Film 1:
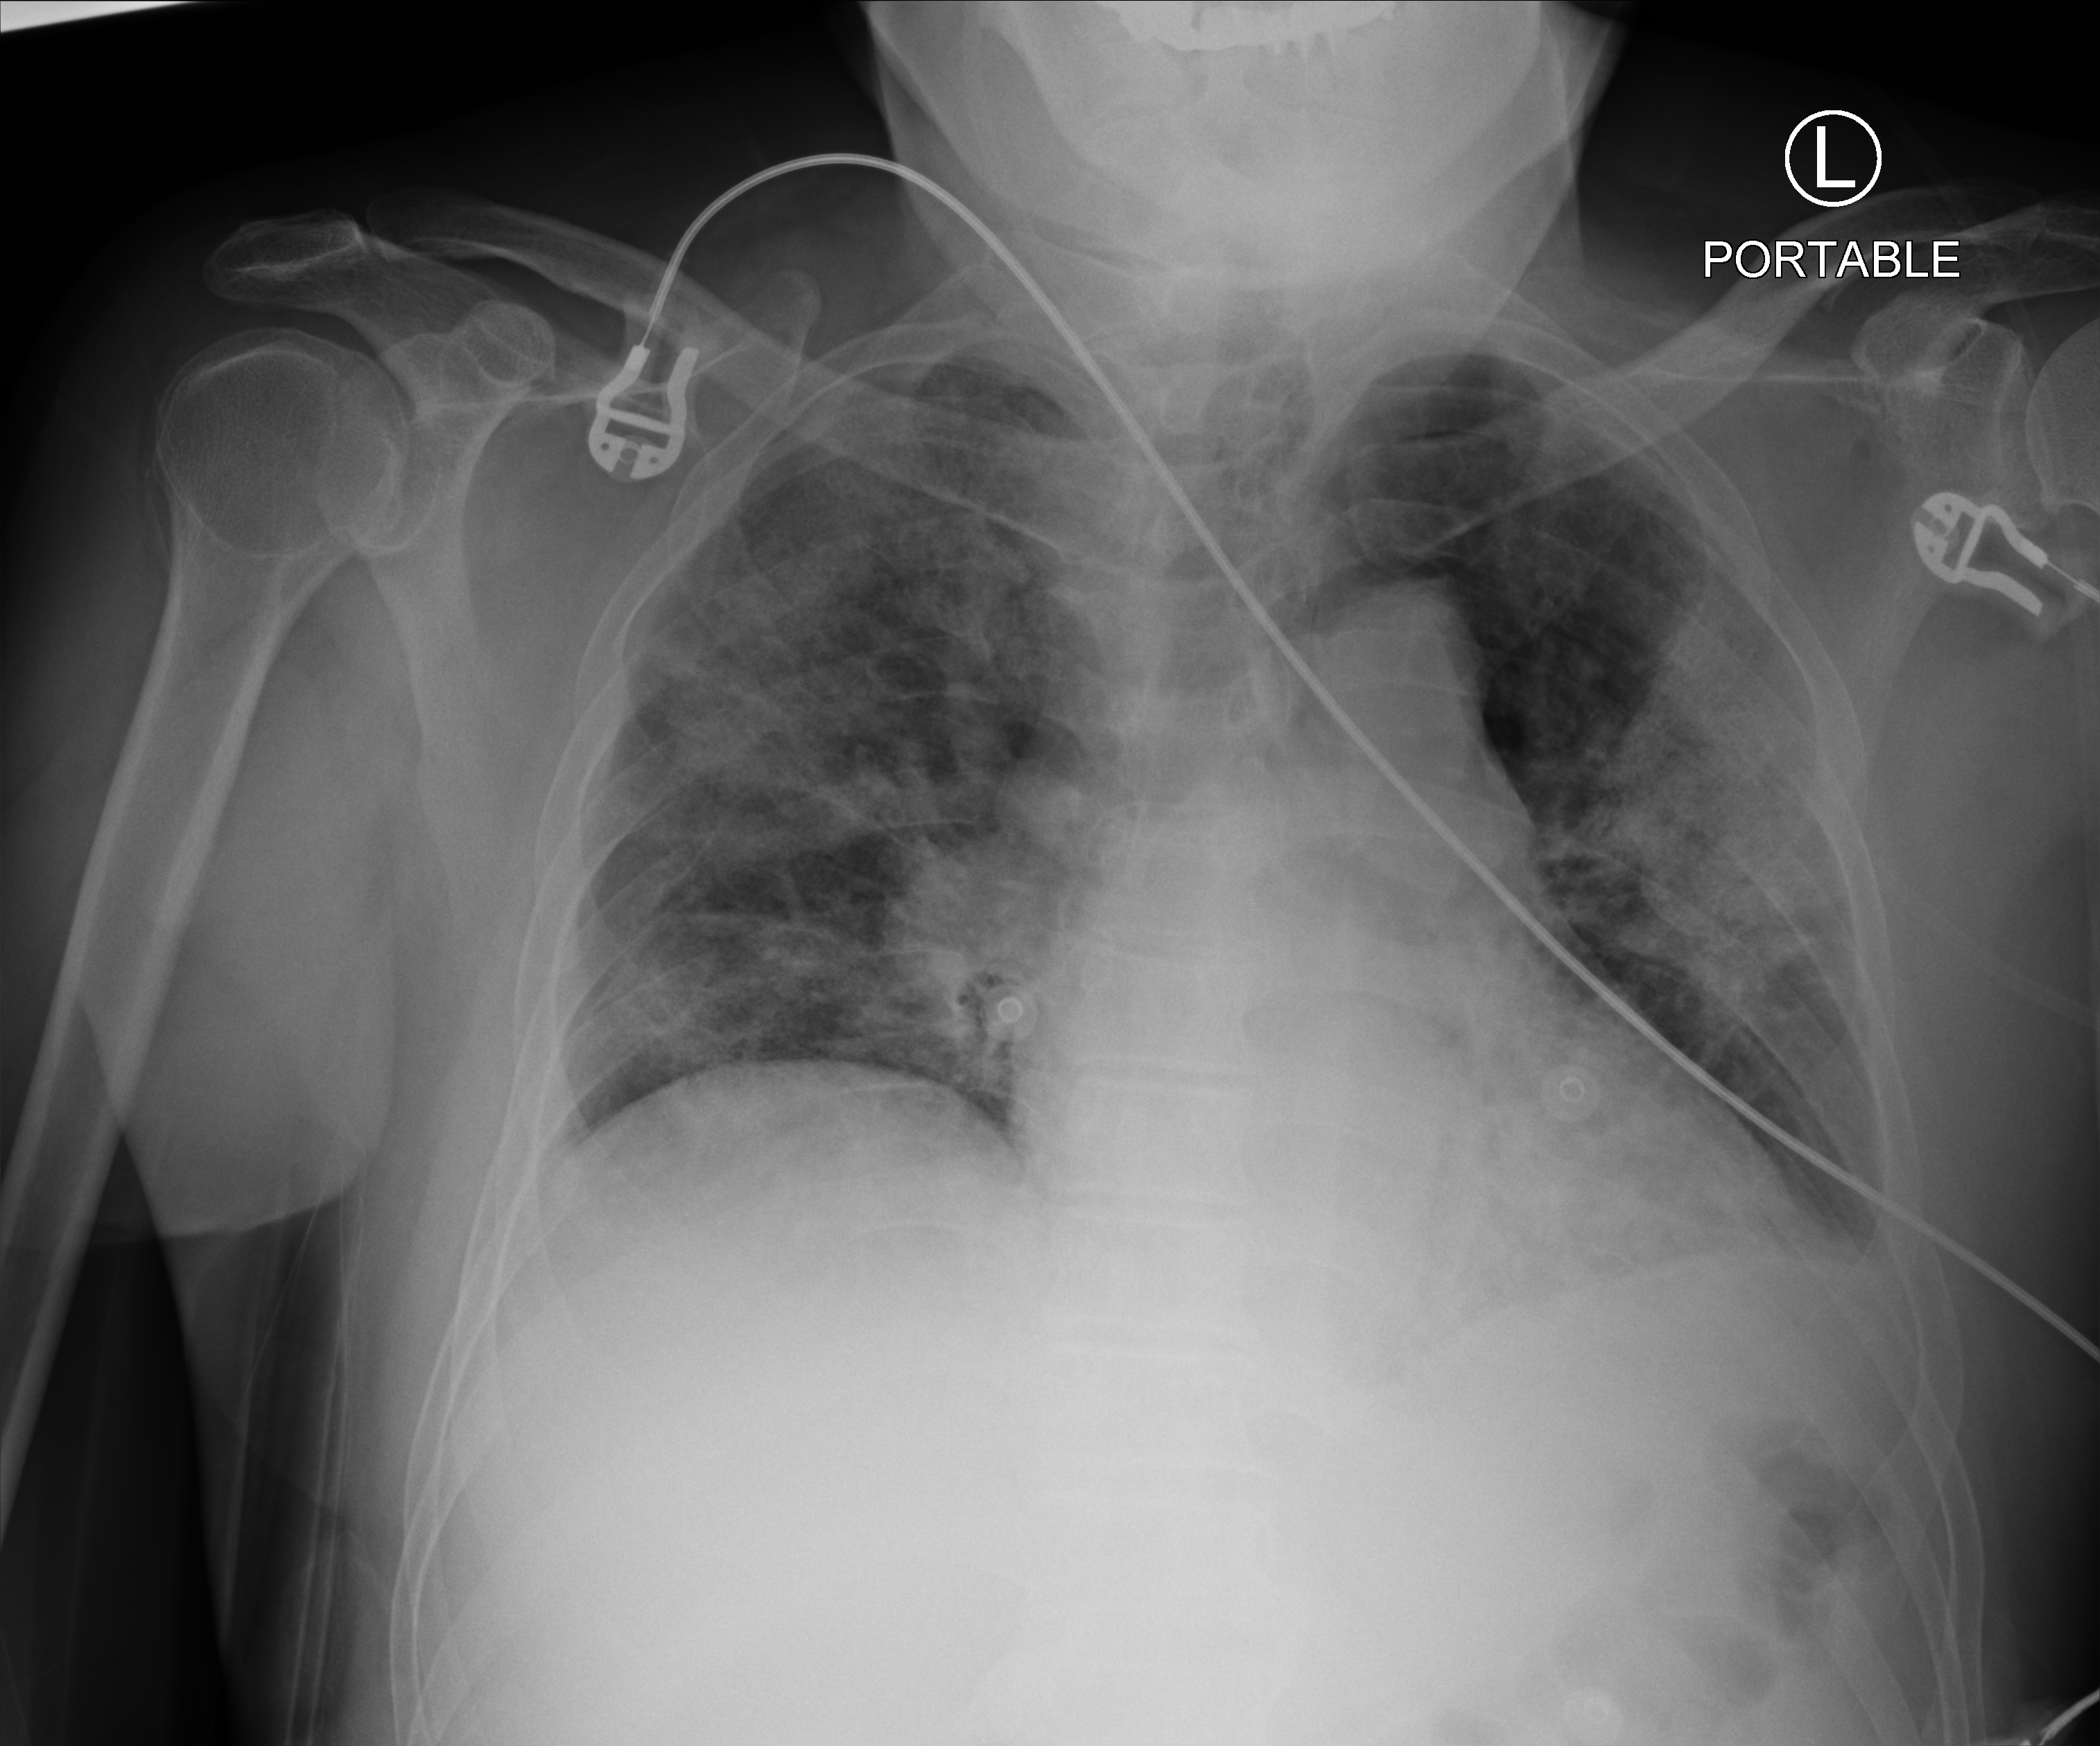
Frontal chest radiograph.
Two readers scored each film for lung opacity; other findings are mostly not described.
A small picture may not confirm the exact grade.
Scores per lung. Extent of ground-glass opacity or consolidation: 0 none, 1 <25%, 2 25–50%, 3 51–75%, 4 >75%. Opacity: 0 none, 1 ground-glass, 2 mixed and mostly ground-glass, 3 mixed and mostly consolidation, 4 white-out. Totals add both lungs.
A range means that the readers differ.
Right lung extent 3–4, opacity 1; left lung extent 3, opacity 1–2. Mean totals: extent 6.5 of 8, opacity 2.5 of 8.
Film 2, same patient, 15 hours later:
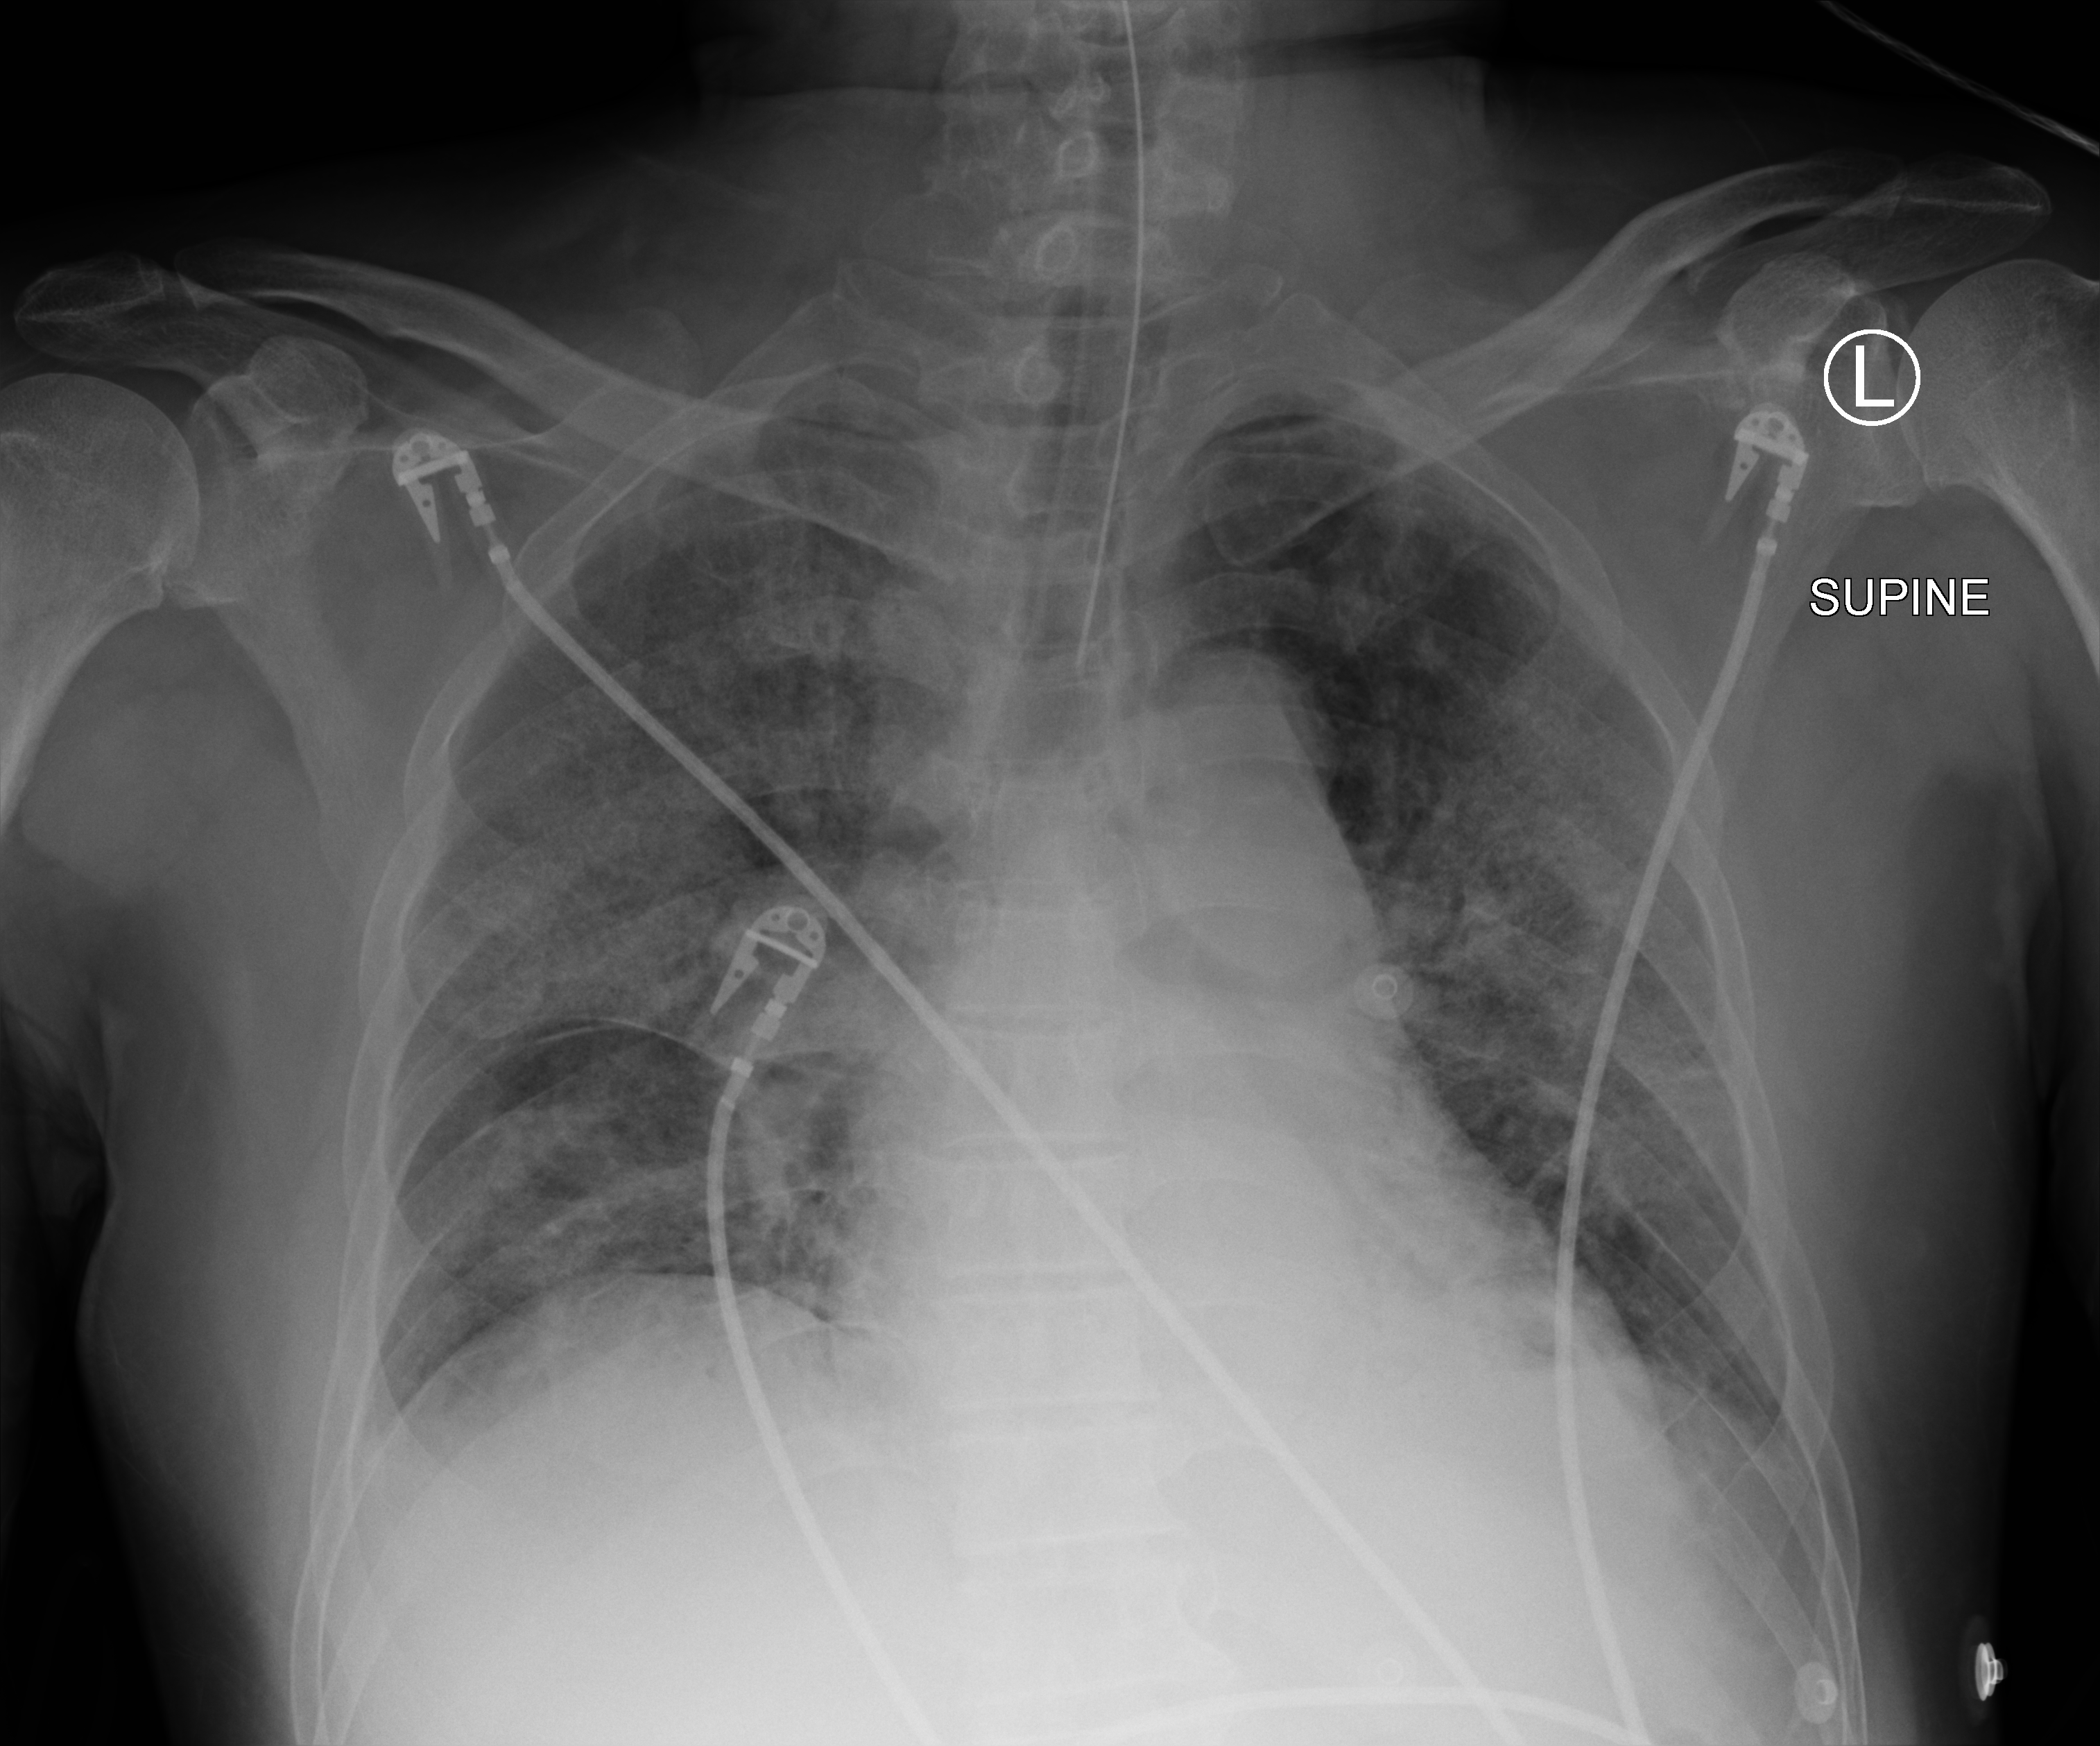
Right lung extent 4, opacity 1; left lung extent 3–4, opacity 1–2. Mean totals: extent 7.5 of 8, opacity 2.5 of 8.
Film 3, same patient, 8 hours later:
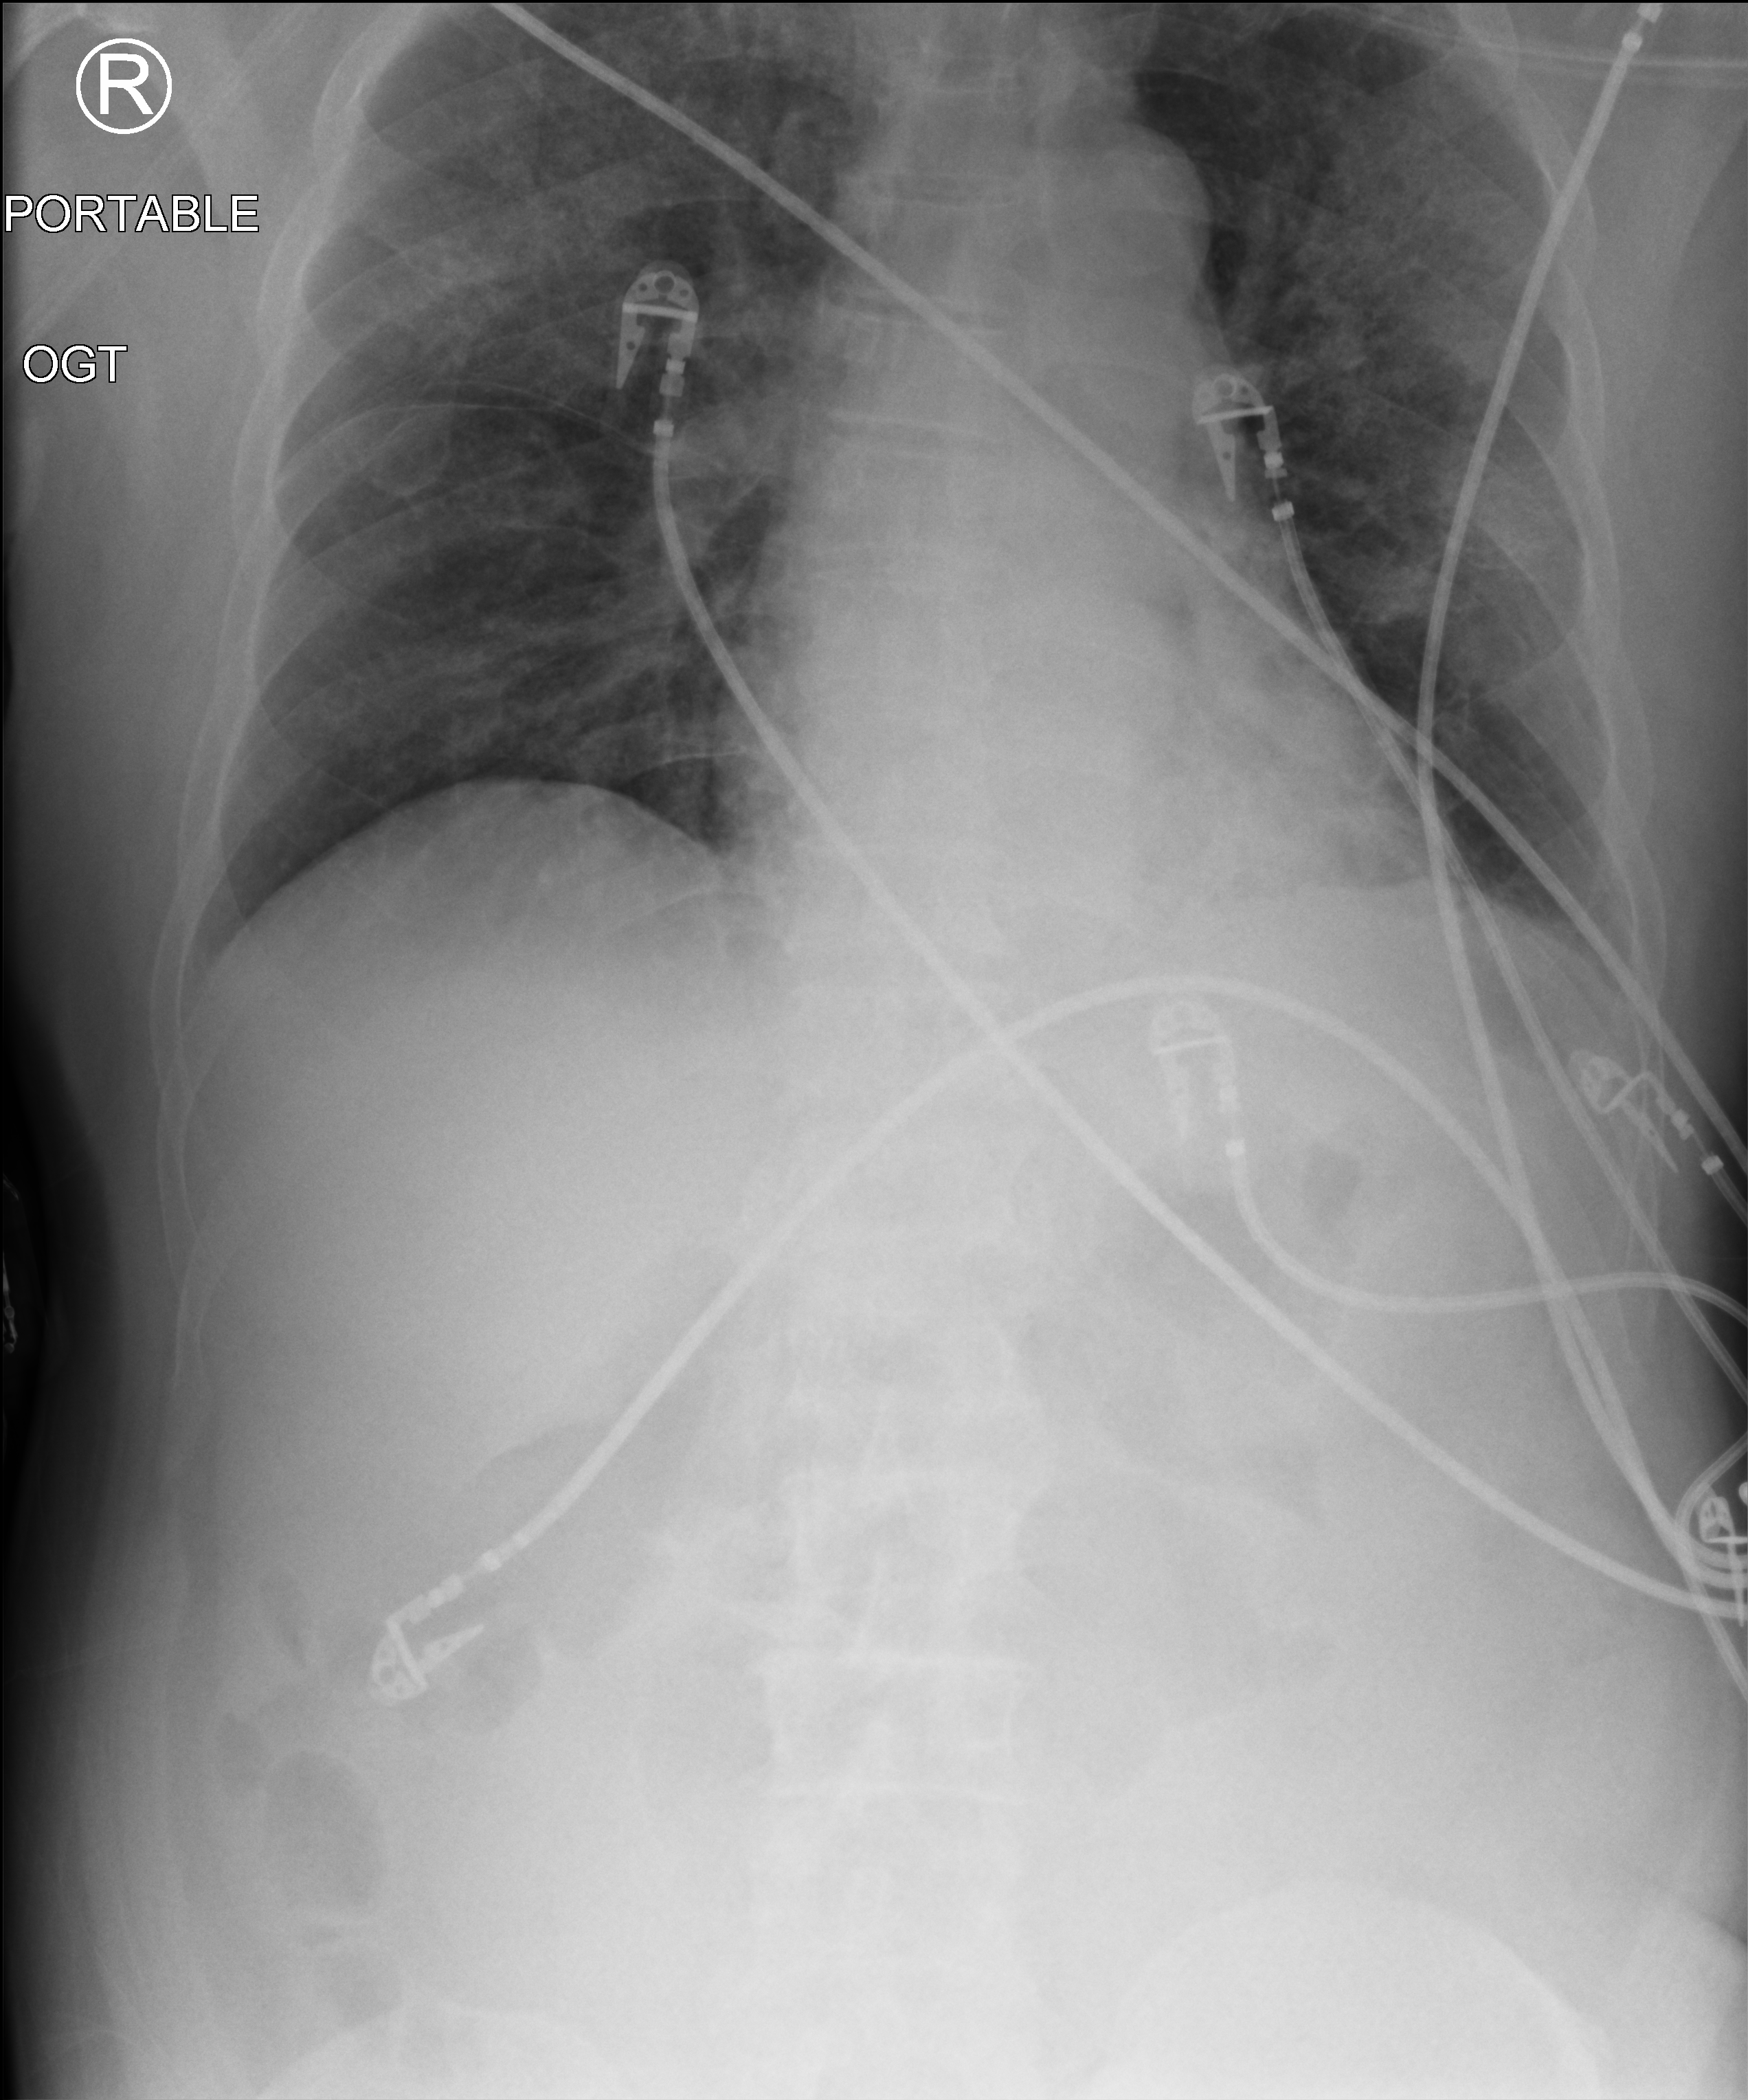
Right lung extent 2–3, opacity 1; left lung extent 3, opacity 1–2. Mean totals: extent 5.5 of 8, opacity 2.5 of 8.
From the first film to the last, mean total extent fell from 6.5 to 5.5 of 8.